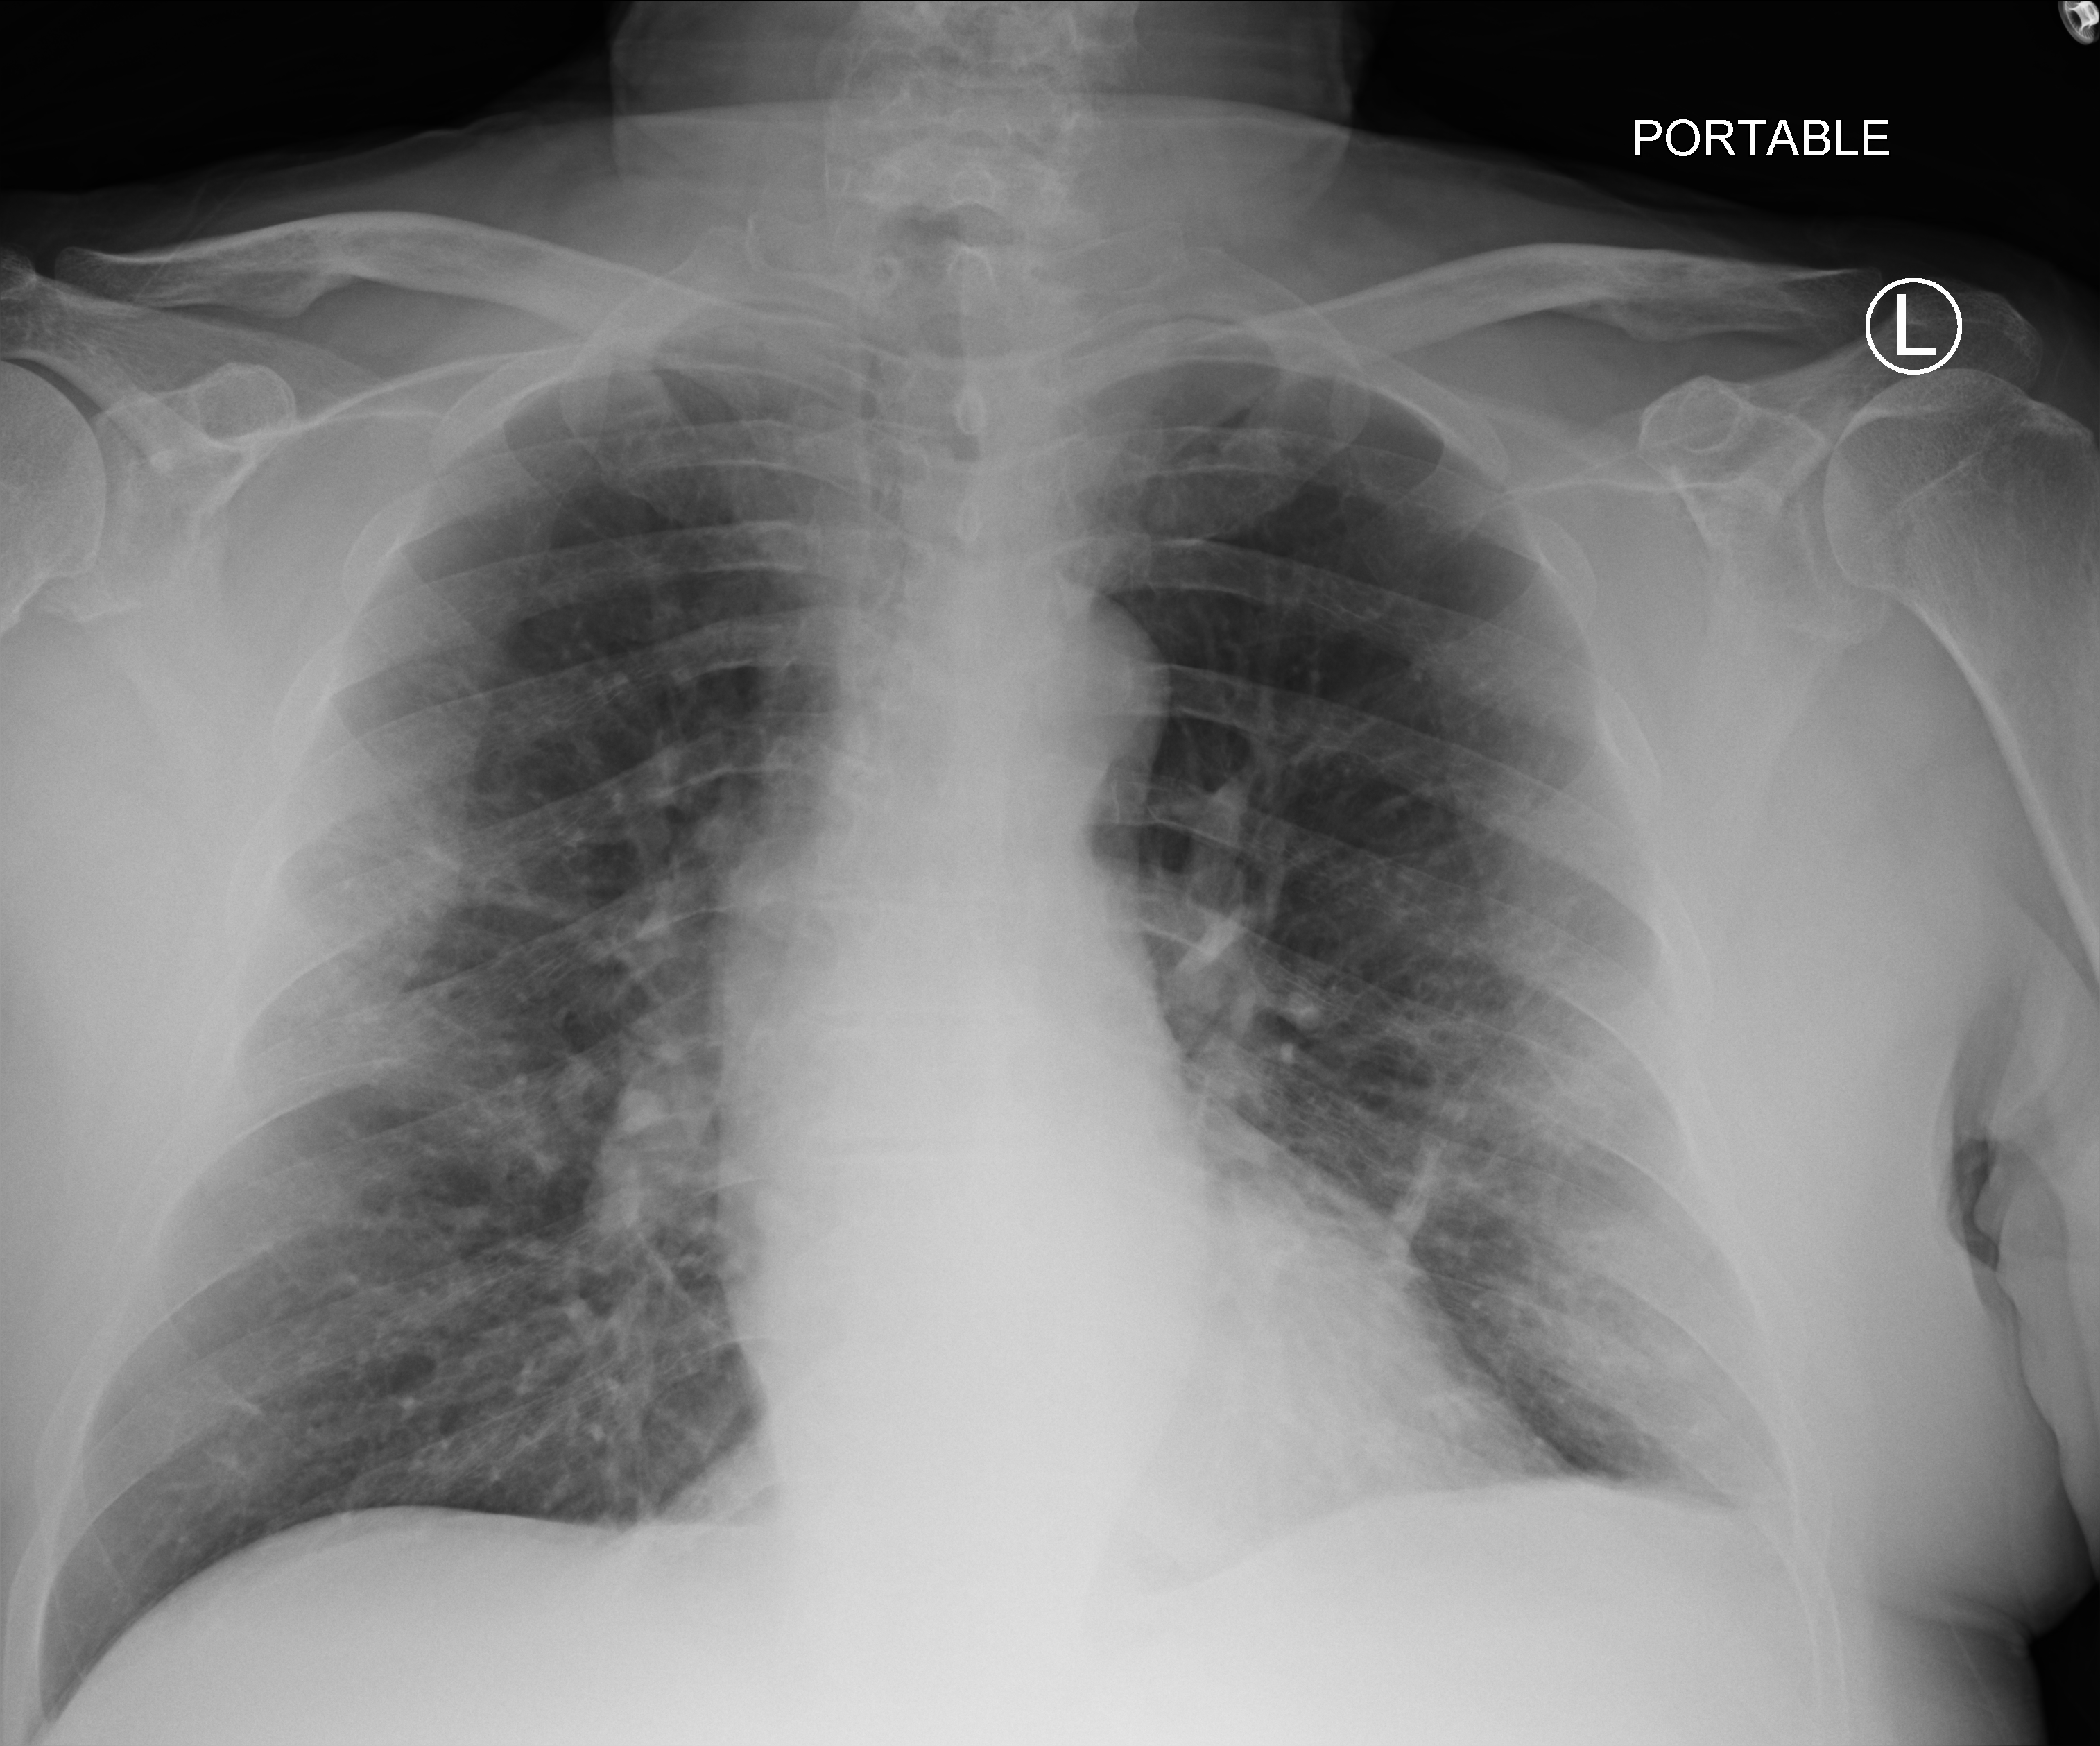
Chest X-ray, frontal view.
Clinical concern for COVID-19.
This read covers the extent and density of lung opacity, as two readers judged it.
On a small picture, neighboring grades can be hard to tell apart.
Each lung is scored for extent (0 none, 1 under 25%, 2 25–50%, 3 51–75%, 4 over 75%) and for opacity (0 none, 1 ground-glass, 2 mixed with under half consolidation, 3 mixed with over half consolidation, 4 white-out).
Reader 1: extent right 1, left 2 (total 3); opacity right 2, left 2 (total 4).
Reader 2: extent right 1, left 2 (total 3); opacity right 2, left 2 (total 4).